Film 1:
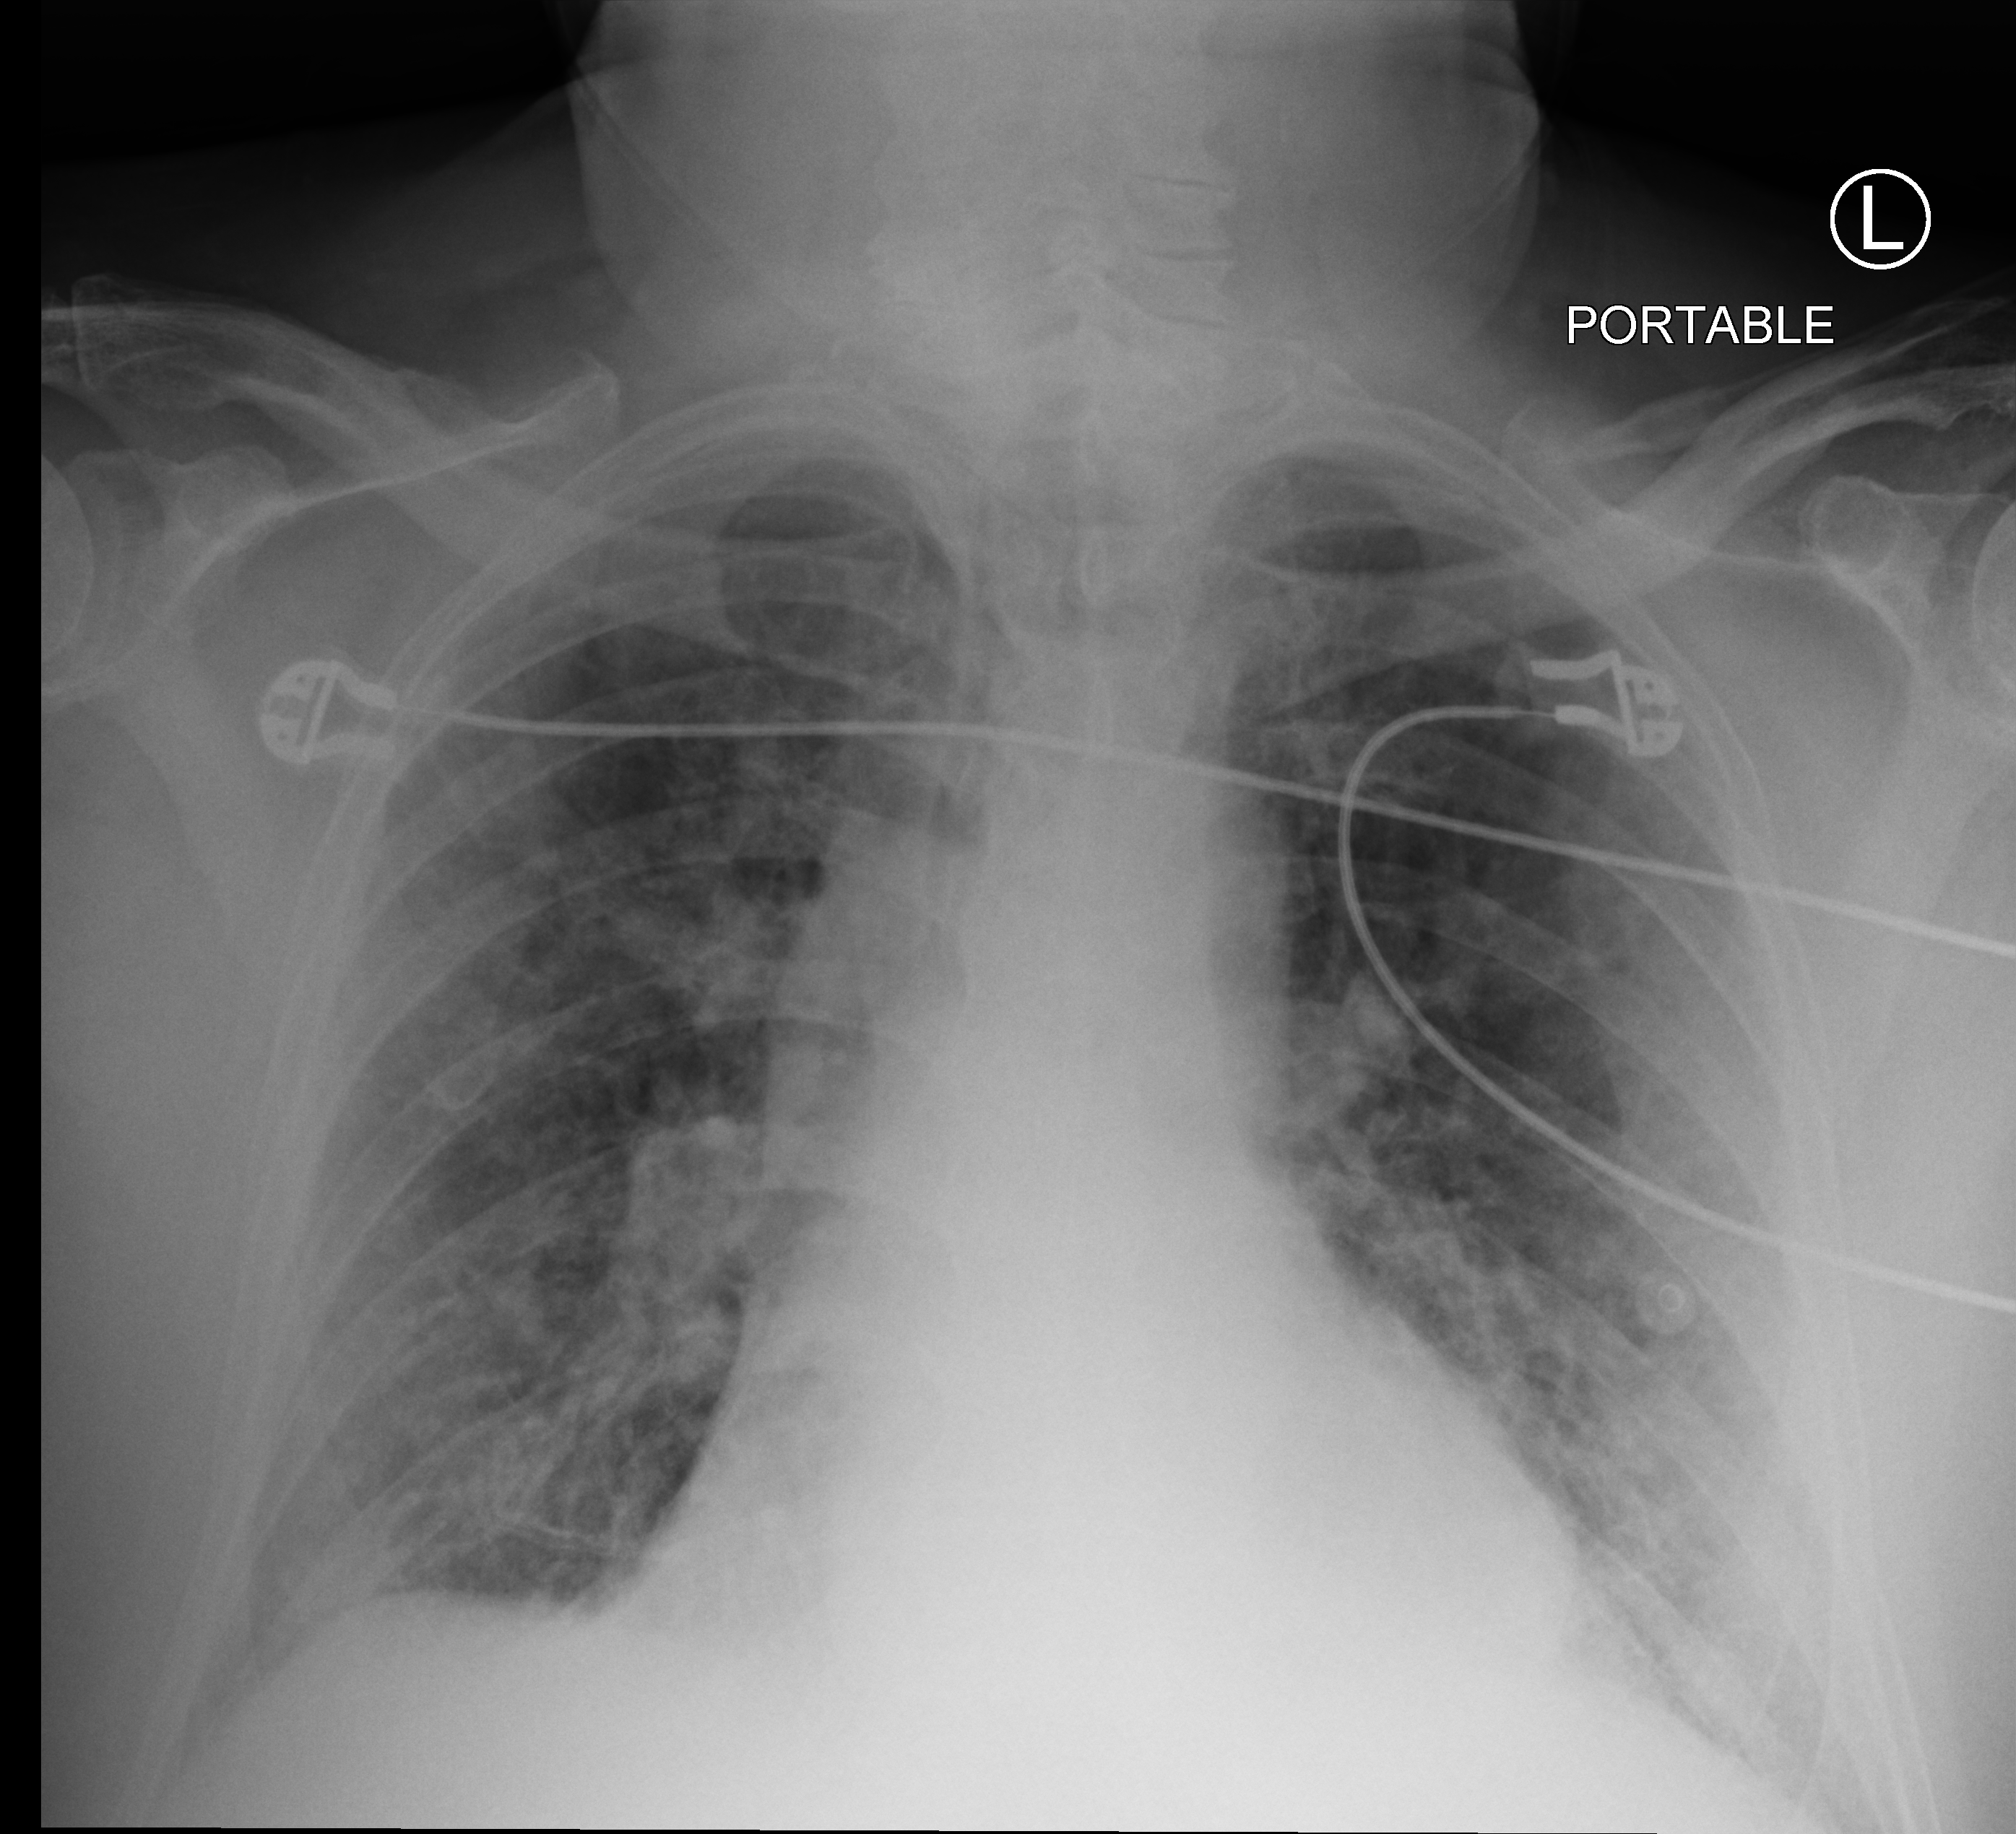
Chest X-ray, frontal view.
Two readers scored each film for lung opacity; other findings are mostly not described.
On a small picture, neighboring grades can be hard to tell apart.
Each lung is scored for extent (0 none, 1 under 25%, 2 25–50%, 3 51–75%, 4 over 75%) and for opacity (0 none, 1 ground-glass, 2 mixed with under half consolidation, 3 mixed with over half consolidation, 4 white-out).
{"reads": [{"right_extent": 2, "right_opacity": 1, "left_extent": 2, "left_opacity": 1}, {"right_extent": 3, "right_opacity": 1, "left_extent": 3, "left_opacity": 1}]}
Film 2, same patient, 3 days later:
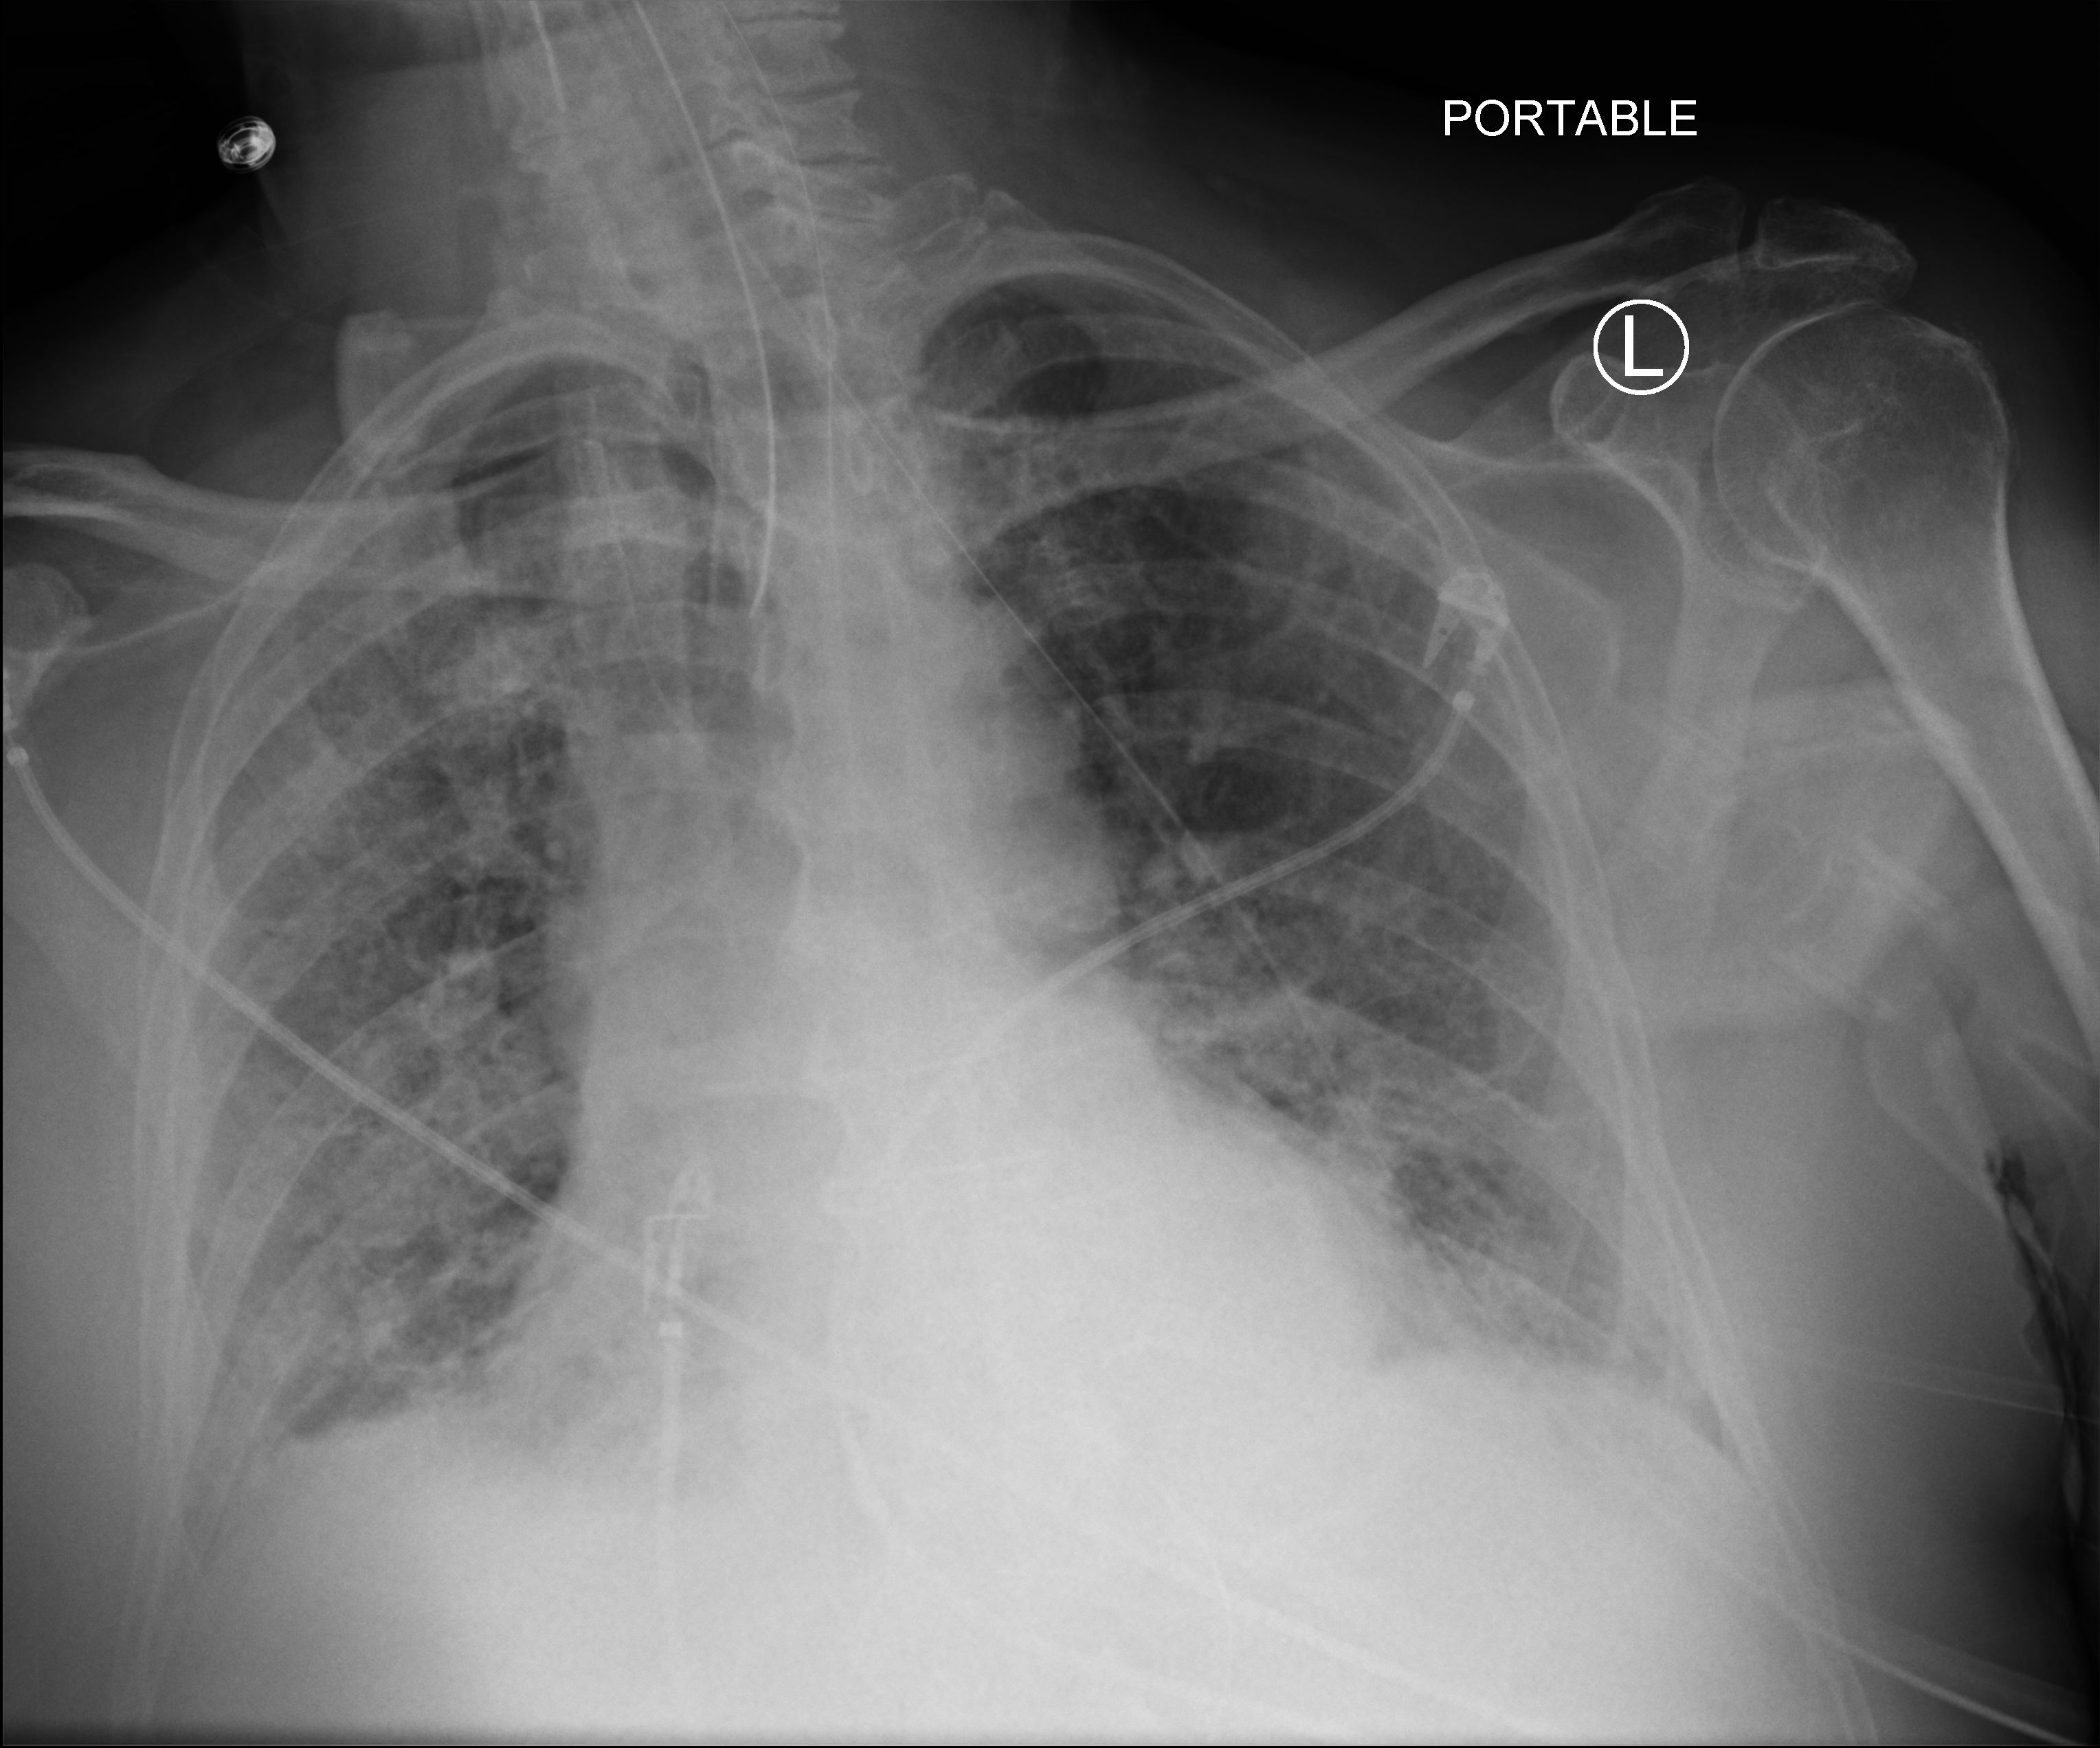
{"reads": [{"right_extent": 3, "right_opacity": 1, "left_extent": 2, "left_opacity": 1}, {"right_extent": 4, "right_opacity": 1, "left_extent": 2, "left_opacity": 1}]}
Mean total extent rose from 5 of 8 on the first film to 5.5 on the last.